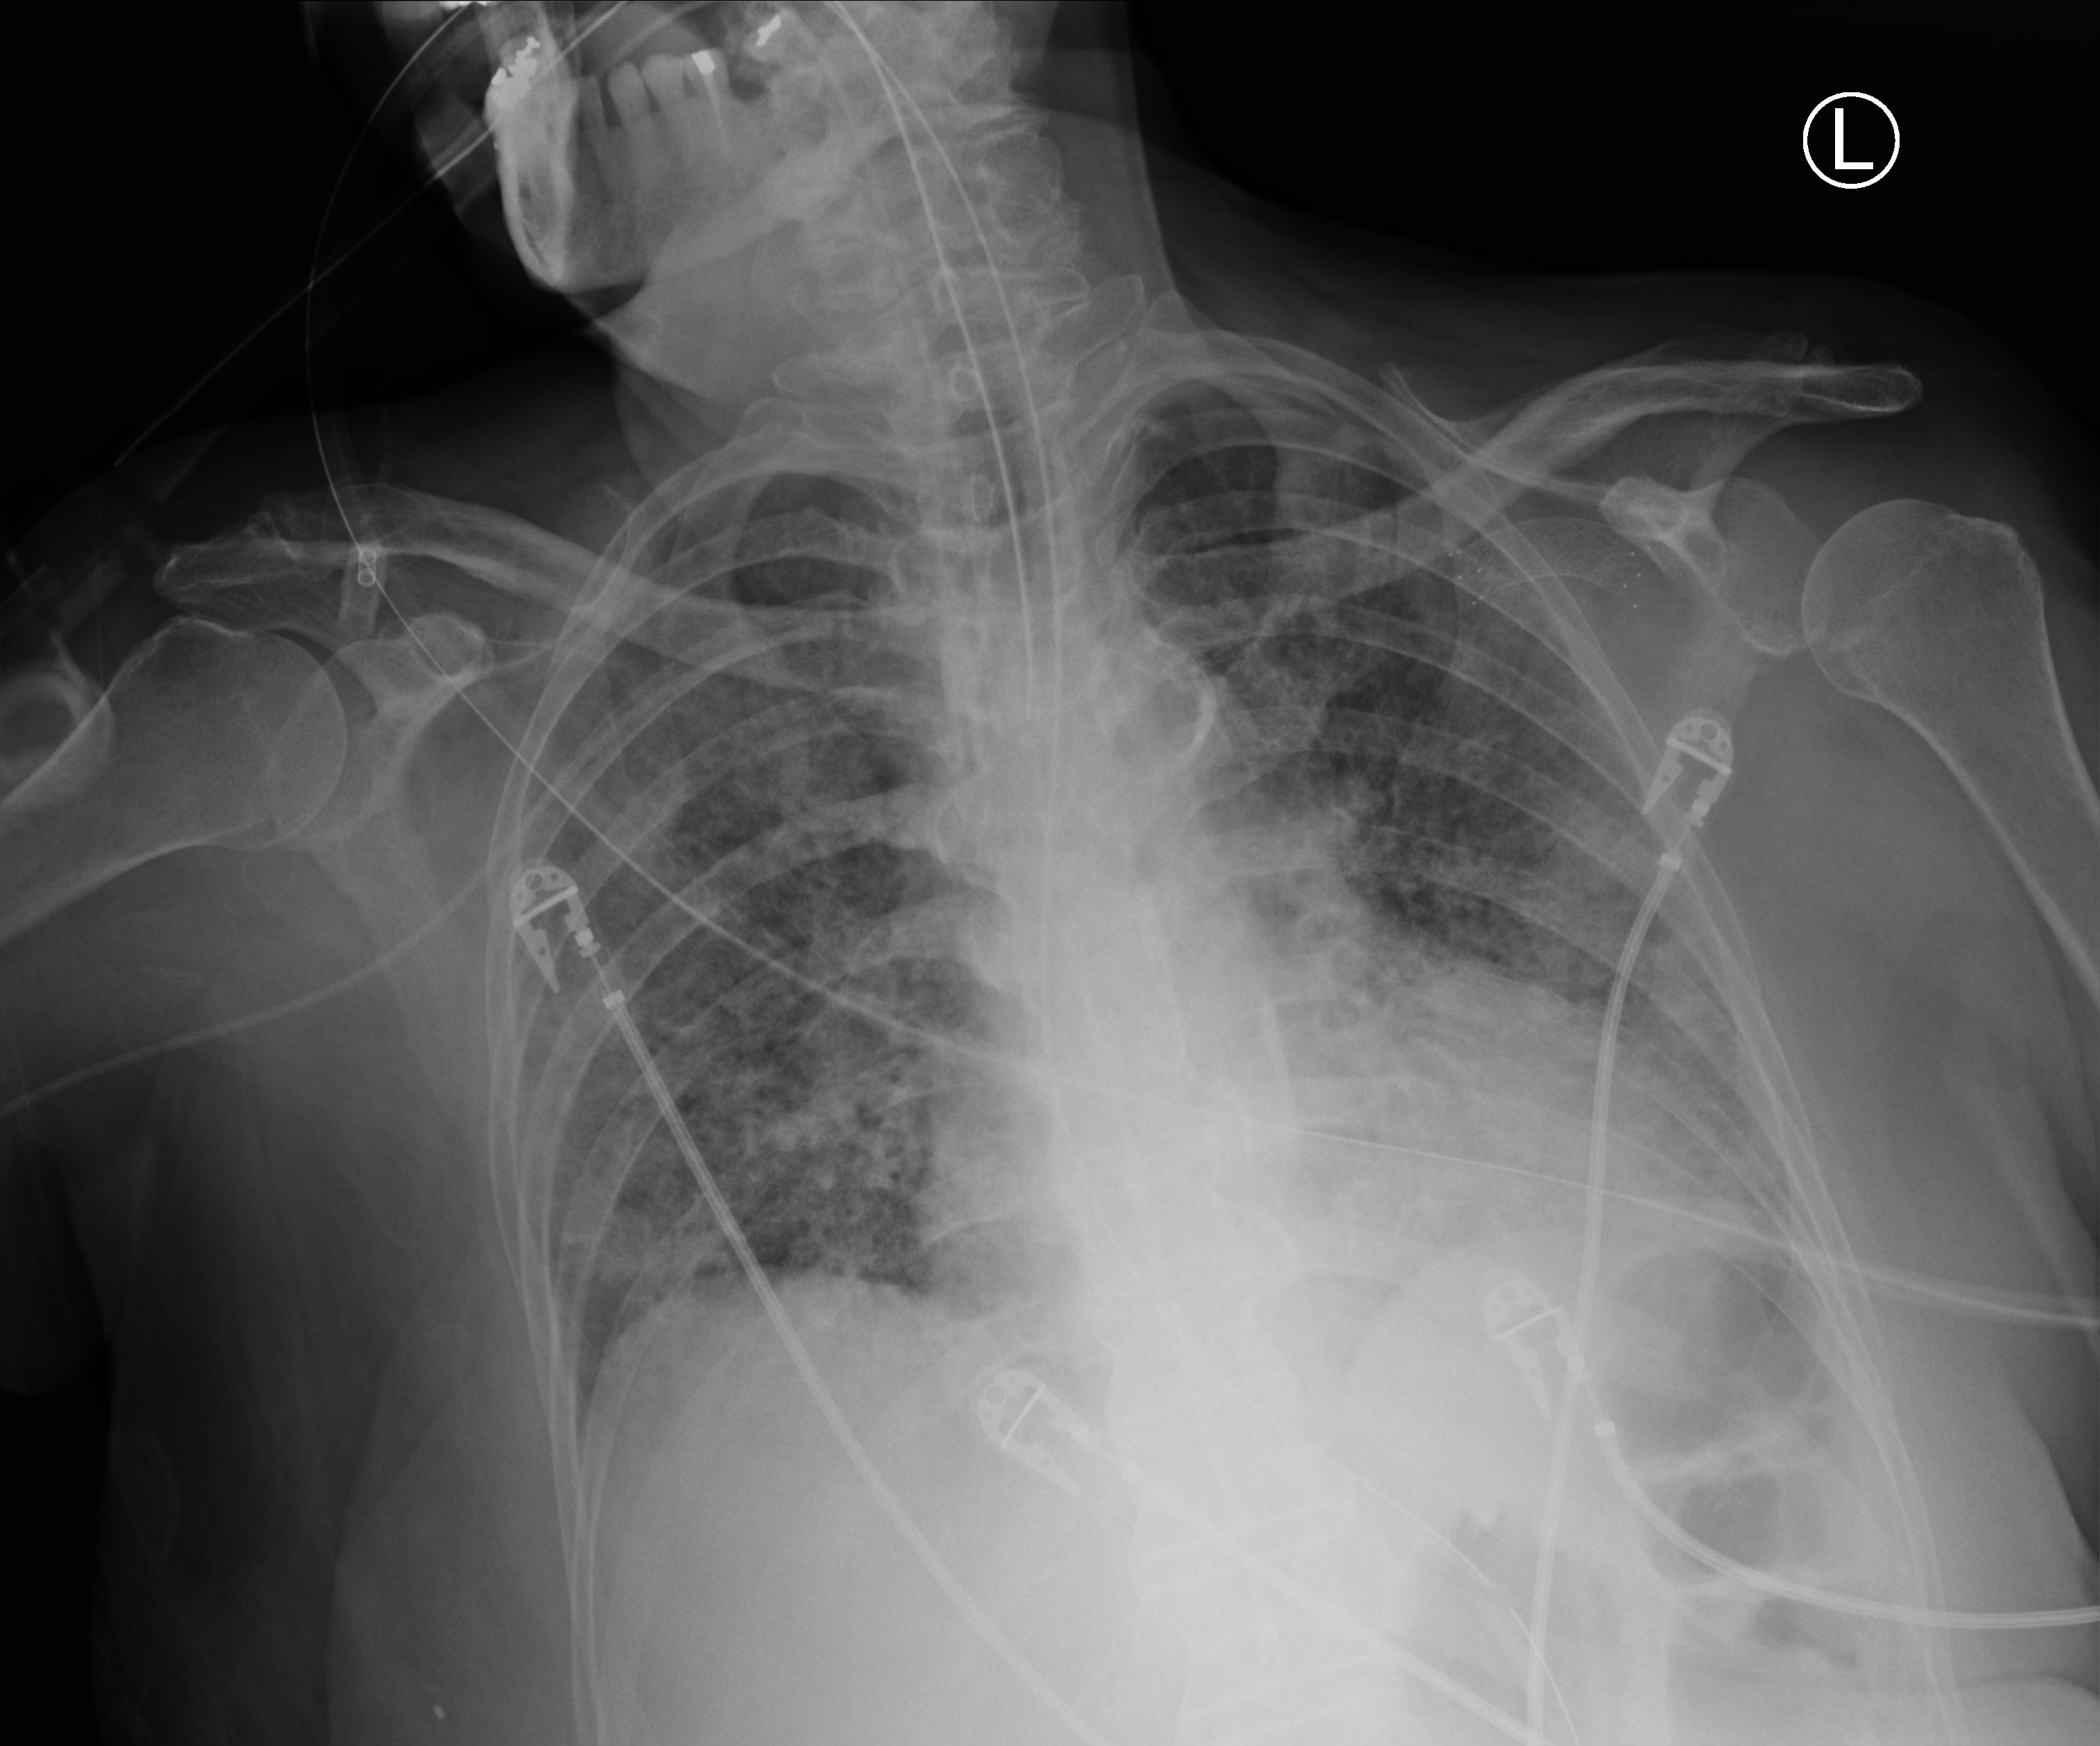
Chest X-ray, frontal view.
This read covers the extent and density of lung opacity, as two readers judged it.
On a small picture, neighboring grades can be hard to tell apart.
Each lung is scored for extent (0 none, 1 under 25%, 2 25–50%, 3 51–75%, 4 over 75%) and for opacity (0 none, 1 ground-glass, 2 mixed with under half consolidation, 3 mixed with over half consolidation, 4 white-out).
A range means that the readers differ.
Right lung extent 3–4, opacity 2; left lung extent 3–4, opacity 2. Mean totals: extent 7 of 8, opacity 4 of 8.